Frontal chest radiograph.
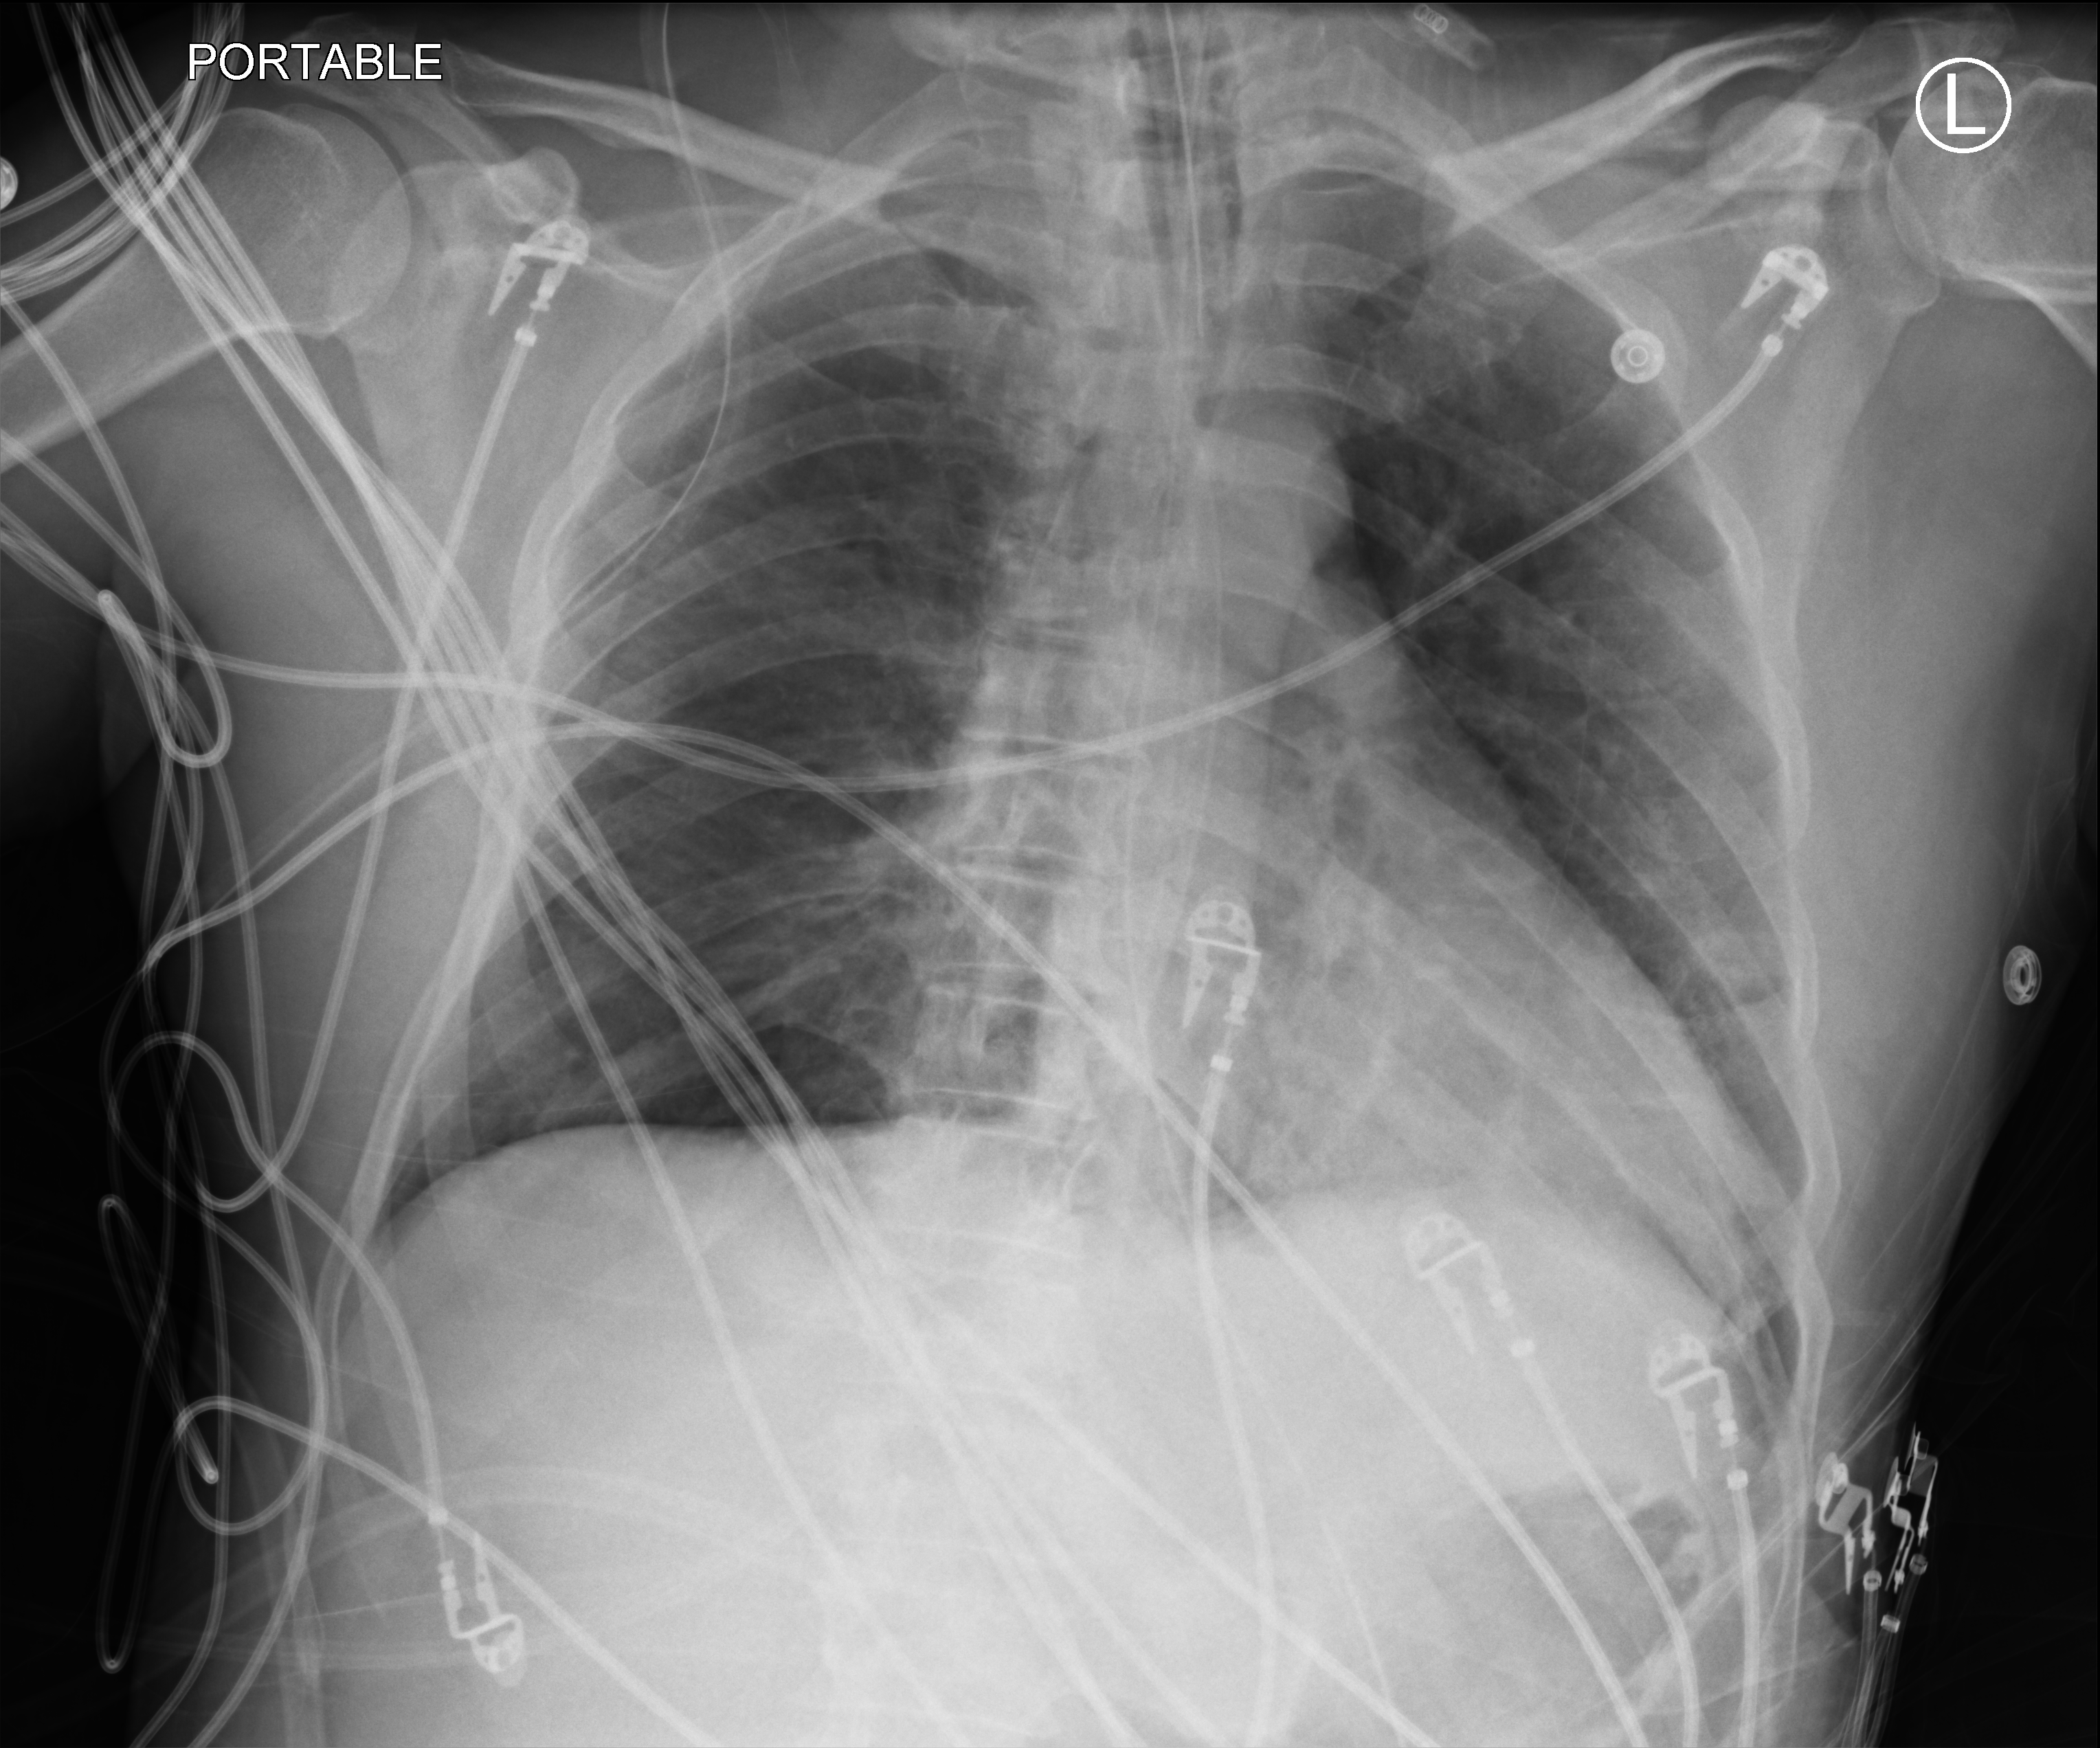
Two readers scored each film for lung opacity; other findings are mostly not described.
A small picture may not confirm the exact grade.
Right lung: clear to one reader; ground-glass opacity involving under 25% to the other. Left lung: ground-glass opacity, involving 25–75% (readers differ).